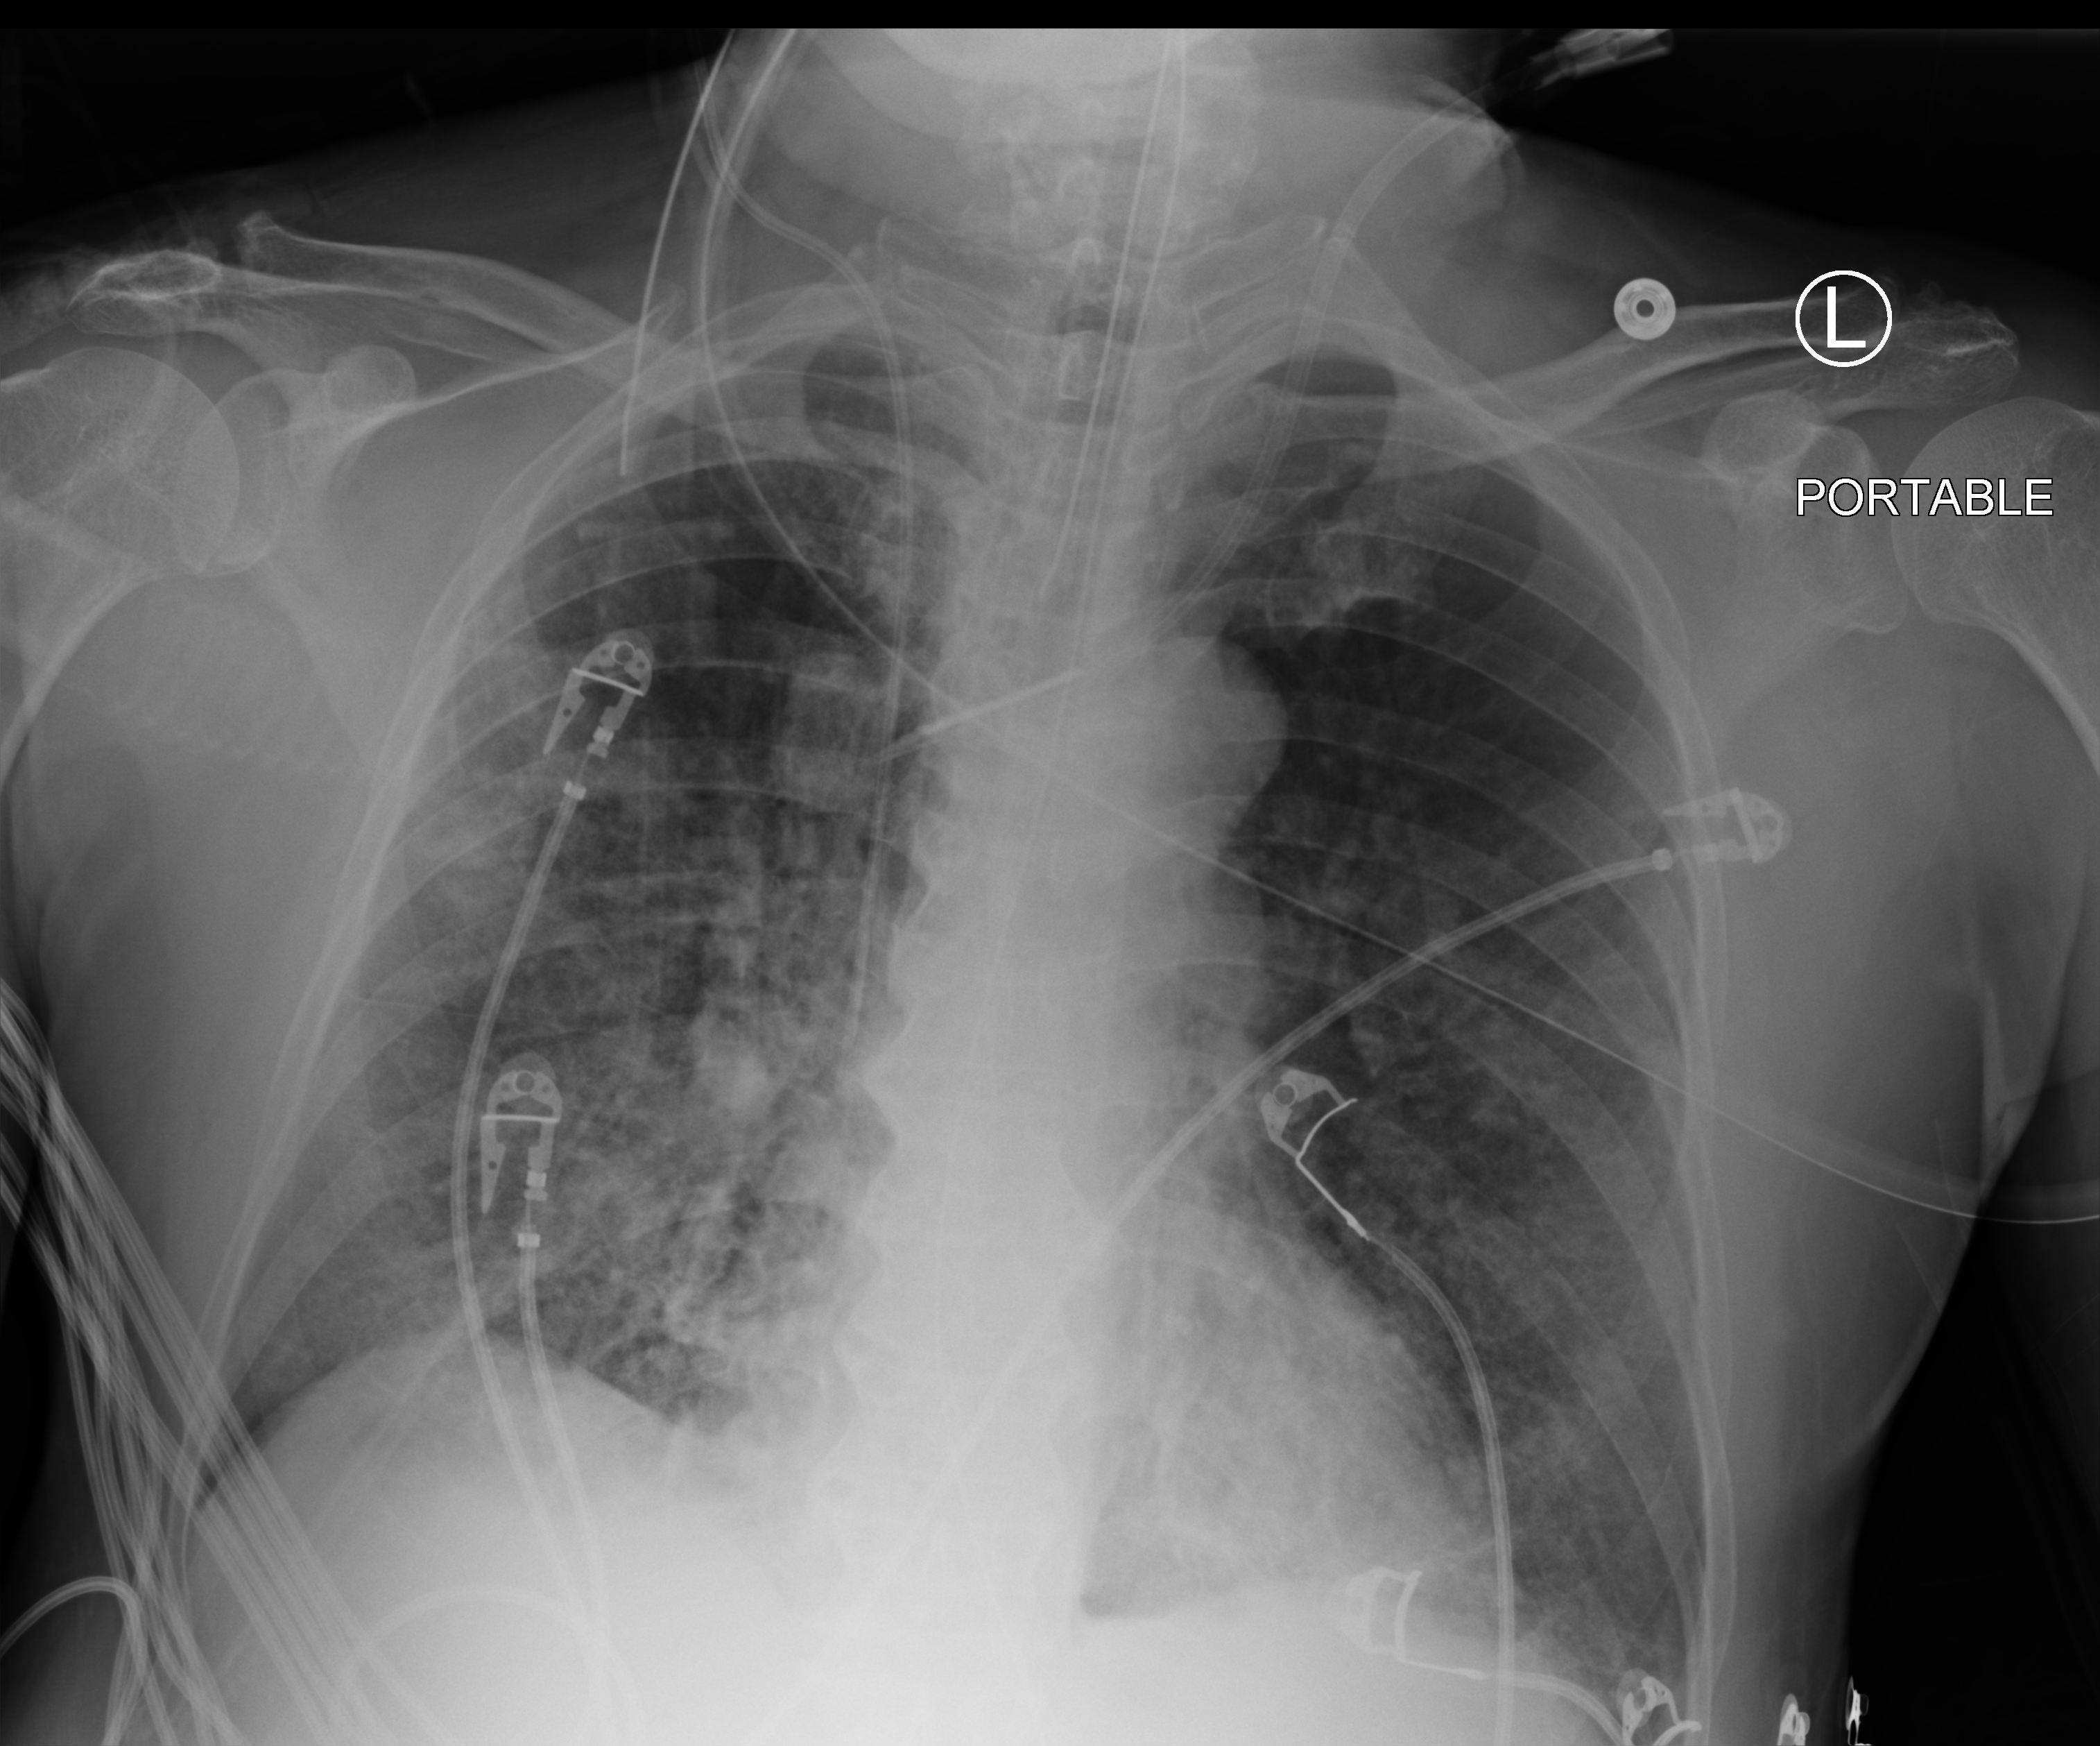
Frontal chest film.
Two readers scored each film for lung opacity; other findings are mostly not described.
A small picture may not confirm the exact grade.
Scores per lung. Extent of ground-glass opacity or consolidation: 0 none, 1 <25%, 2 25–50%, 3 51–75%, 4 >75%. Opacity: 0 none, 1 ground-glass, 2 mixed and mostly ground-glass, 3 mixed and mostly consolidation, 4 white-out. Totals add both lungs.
{"reads": [{"right_extent": 4, "right_opacity": 2, "left_extent": 3, "left_opacity": 2}, {"right_extent": 3, "right_opacity": 2, "left_extent": 2, "left_opacity": 2}]}